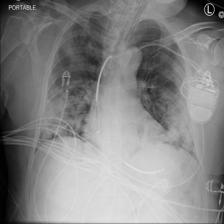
Frontal chest radiograph.
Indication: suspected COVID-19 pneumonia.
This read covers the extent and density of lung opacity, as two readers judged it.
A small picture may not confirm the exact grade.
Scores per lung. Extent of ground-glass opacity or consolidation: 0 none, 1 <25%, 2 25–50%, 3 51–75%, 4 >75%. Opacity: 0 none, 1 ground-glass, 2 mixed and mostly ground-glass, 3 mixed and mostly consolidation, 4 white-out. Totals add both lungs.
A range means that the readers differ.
Right lung extent 3, opacity 3; left lung extent 2–3, opacity 3. Mean totals: extent 5.5 of 8, opacity 6 of 8.